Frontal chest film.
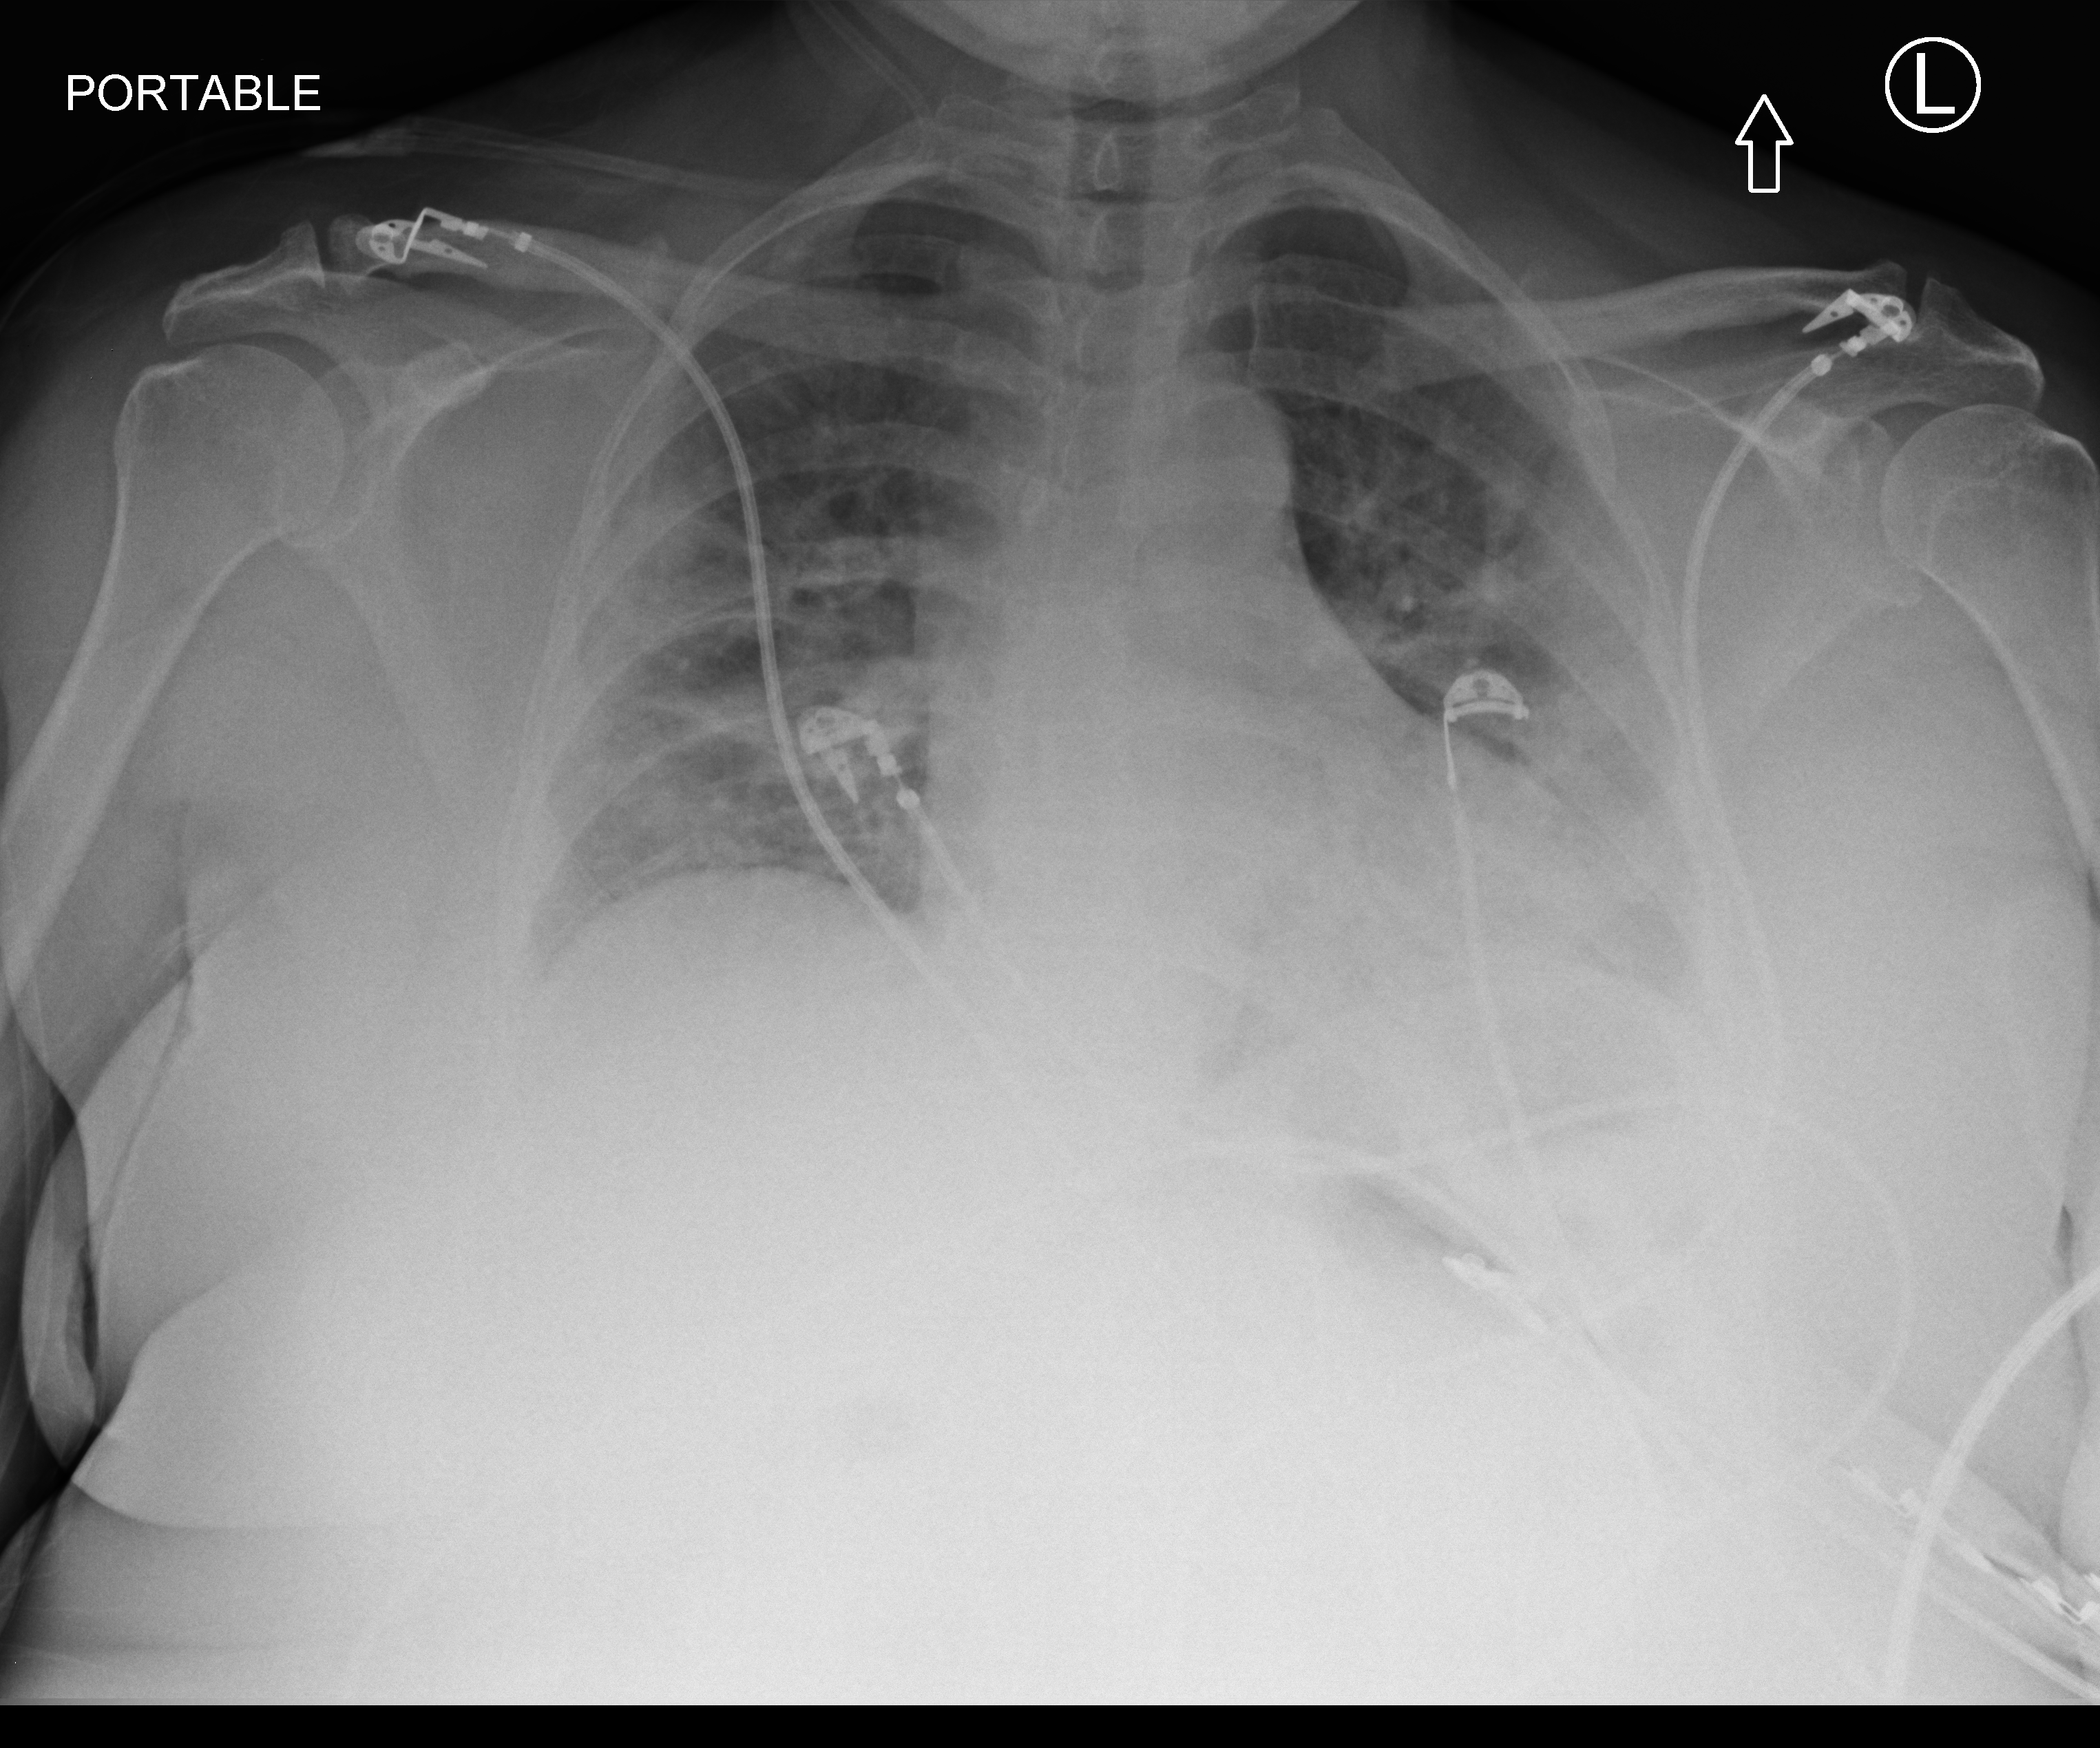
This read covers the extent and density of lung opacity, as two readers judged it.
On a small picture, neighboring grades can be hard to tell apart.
Right lung: one reader saw ground-glass opacity, involving 51–75%; the other saw mixed opacity, mostly ground-glass, involving 51–75%. Left lung: one reader saw ground-glass opacity, involving 51–75%; the other saw mixed opacity, mostly ground-glass, involving 51–75%.